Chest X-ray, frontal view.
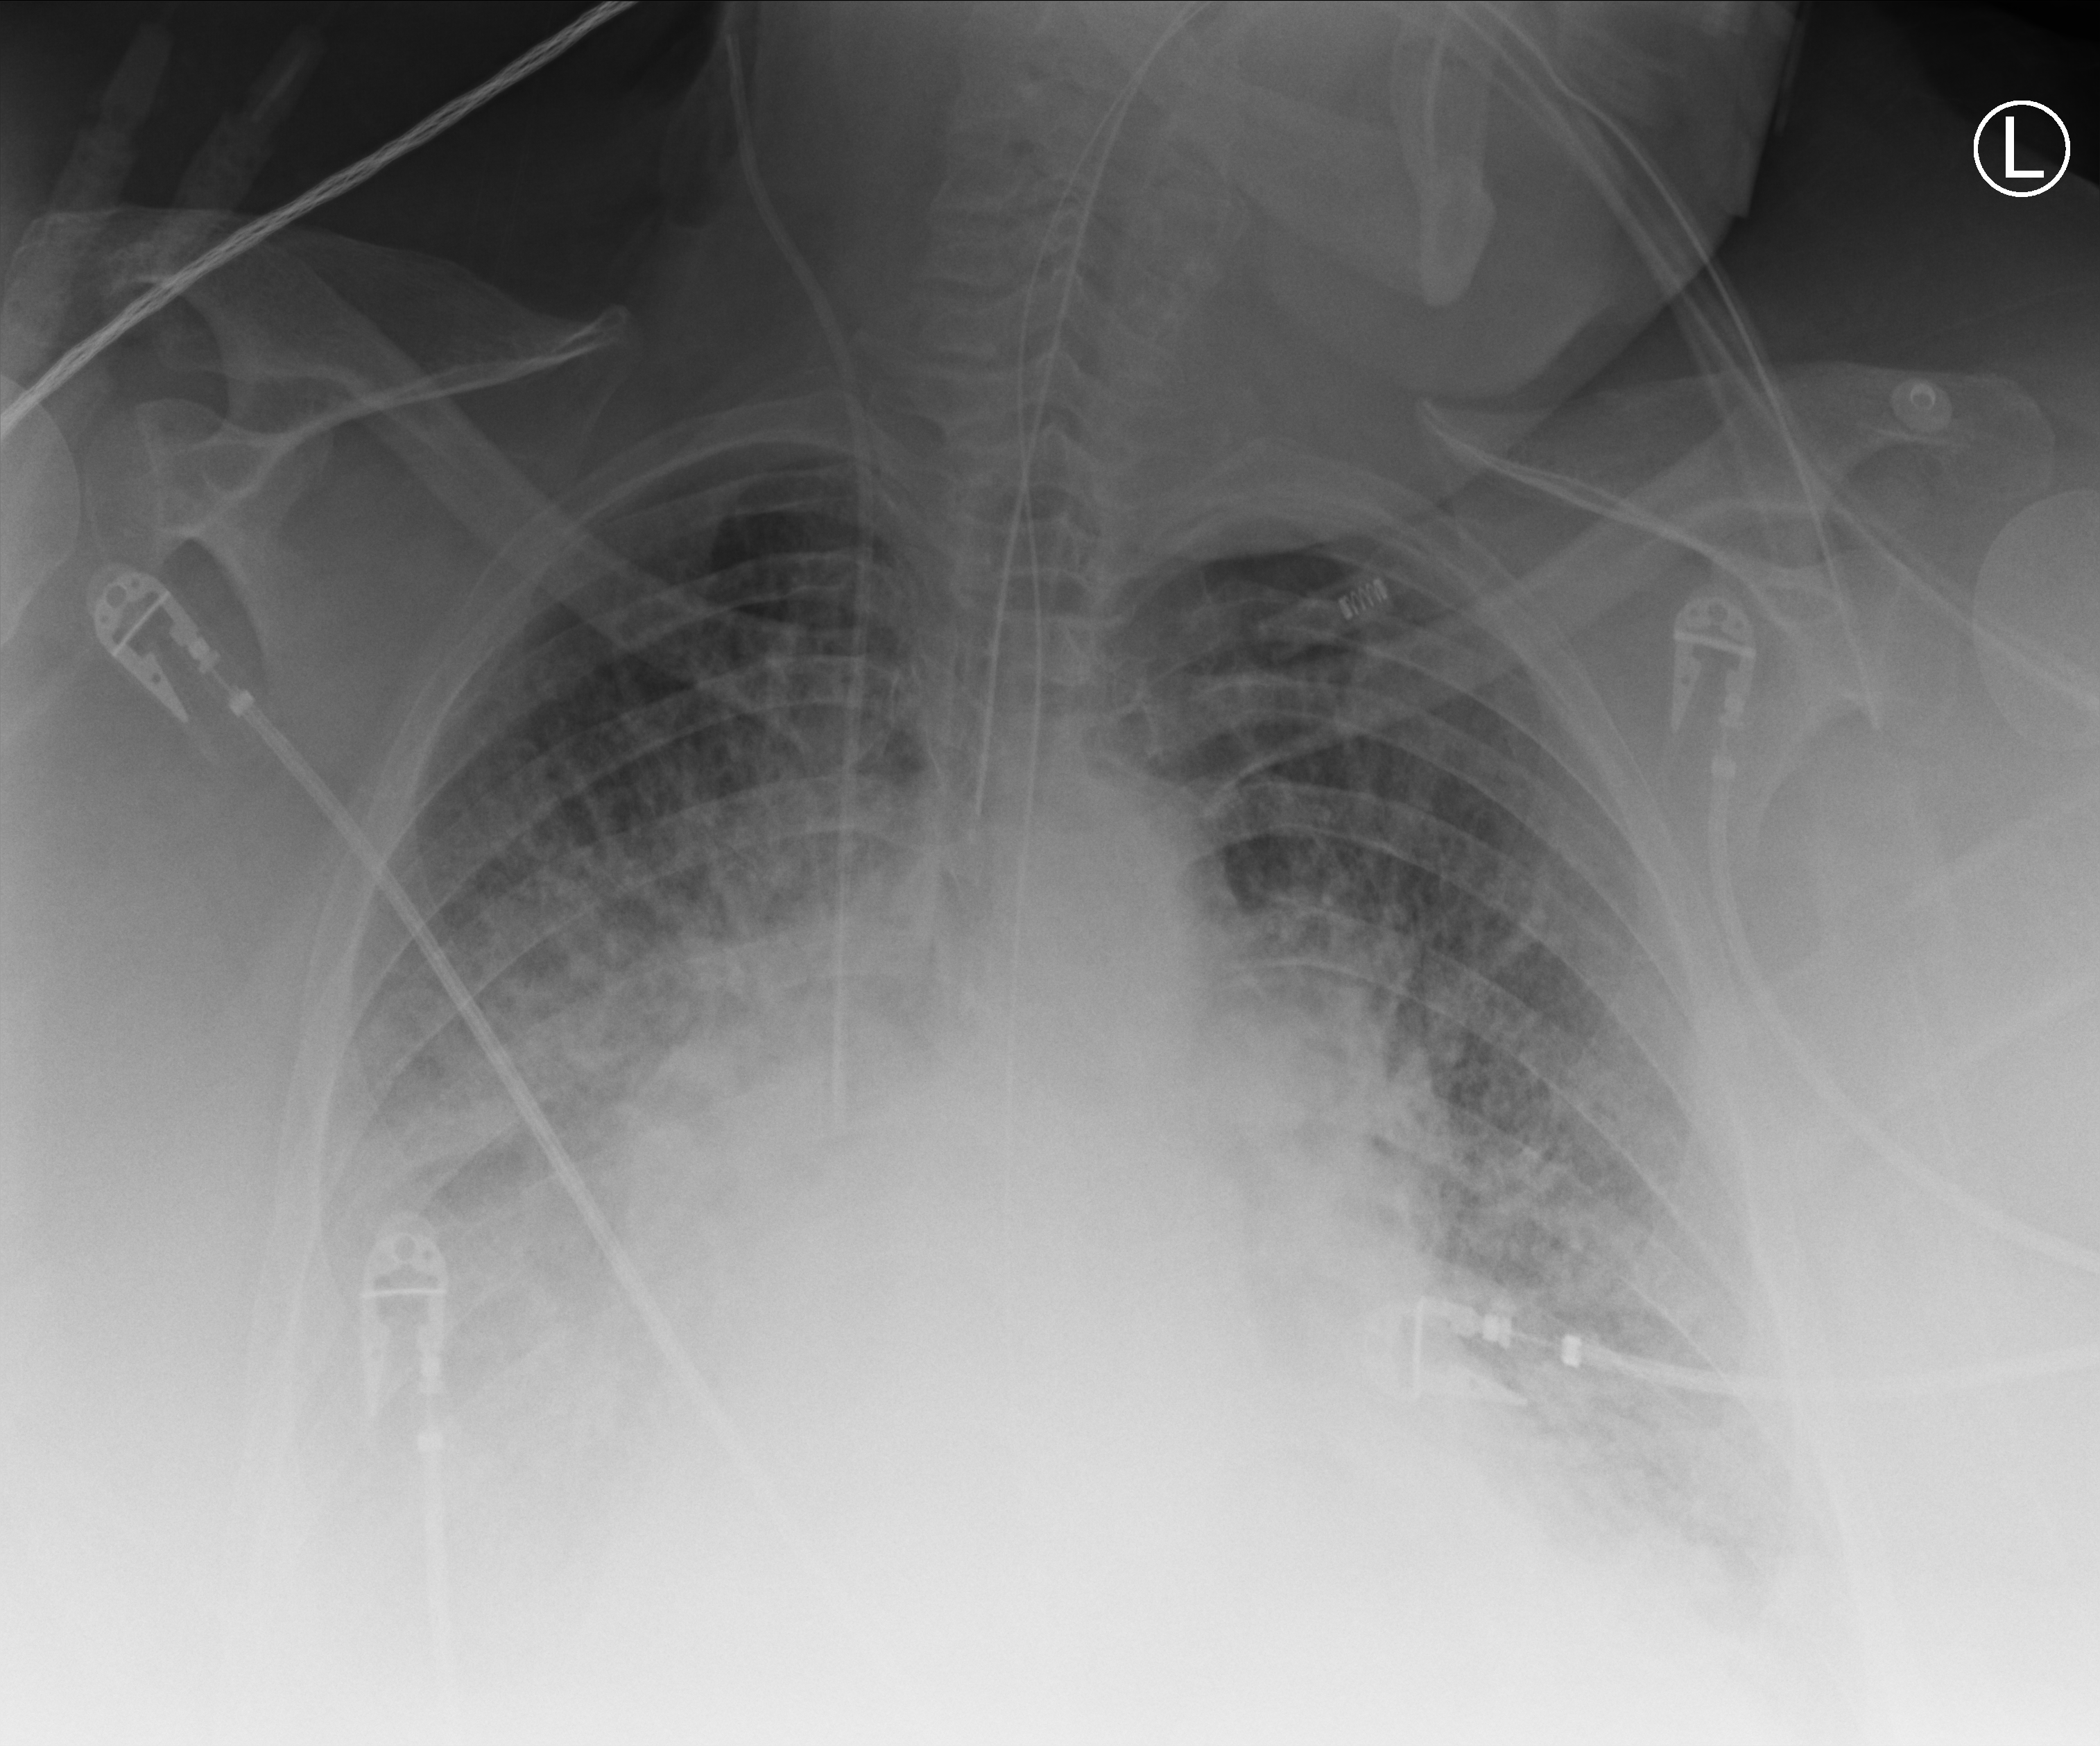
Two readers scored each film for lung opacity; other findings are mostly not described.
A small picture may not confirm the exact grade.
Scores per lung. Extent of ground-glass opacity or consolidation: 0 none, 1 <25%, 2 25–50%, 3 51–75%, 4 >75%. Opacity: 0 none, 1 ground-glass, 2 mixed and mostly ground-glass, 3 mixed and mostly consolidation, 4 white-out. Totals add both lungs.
Reader 1: extent right 3, left 3 (total 6); opacity right 3, left 3 (total 6).
Reader 2: extent right 4, left 2 (total 6); opacity right 3, left 2 (total 5).